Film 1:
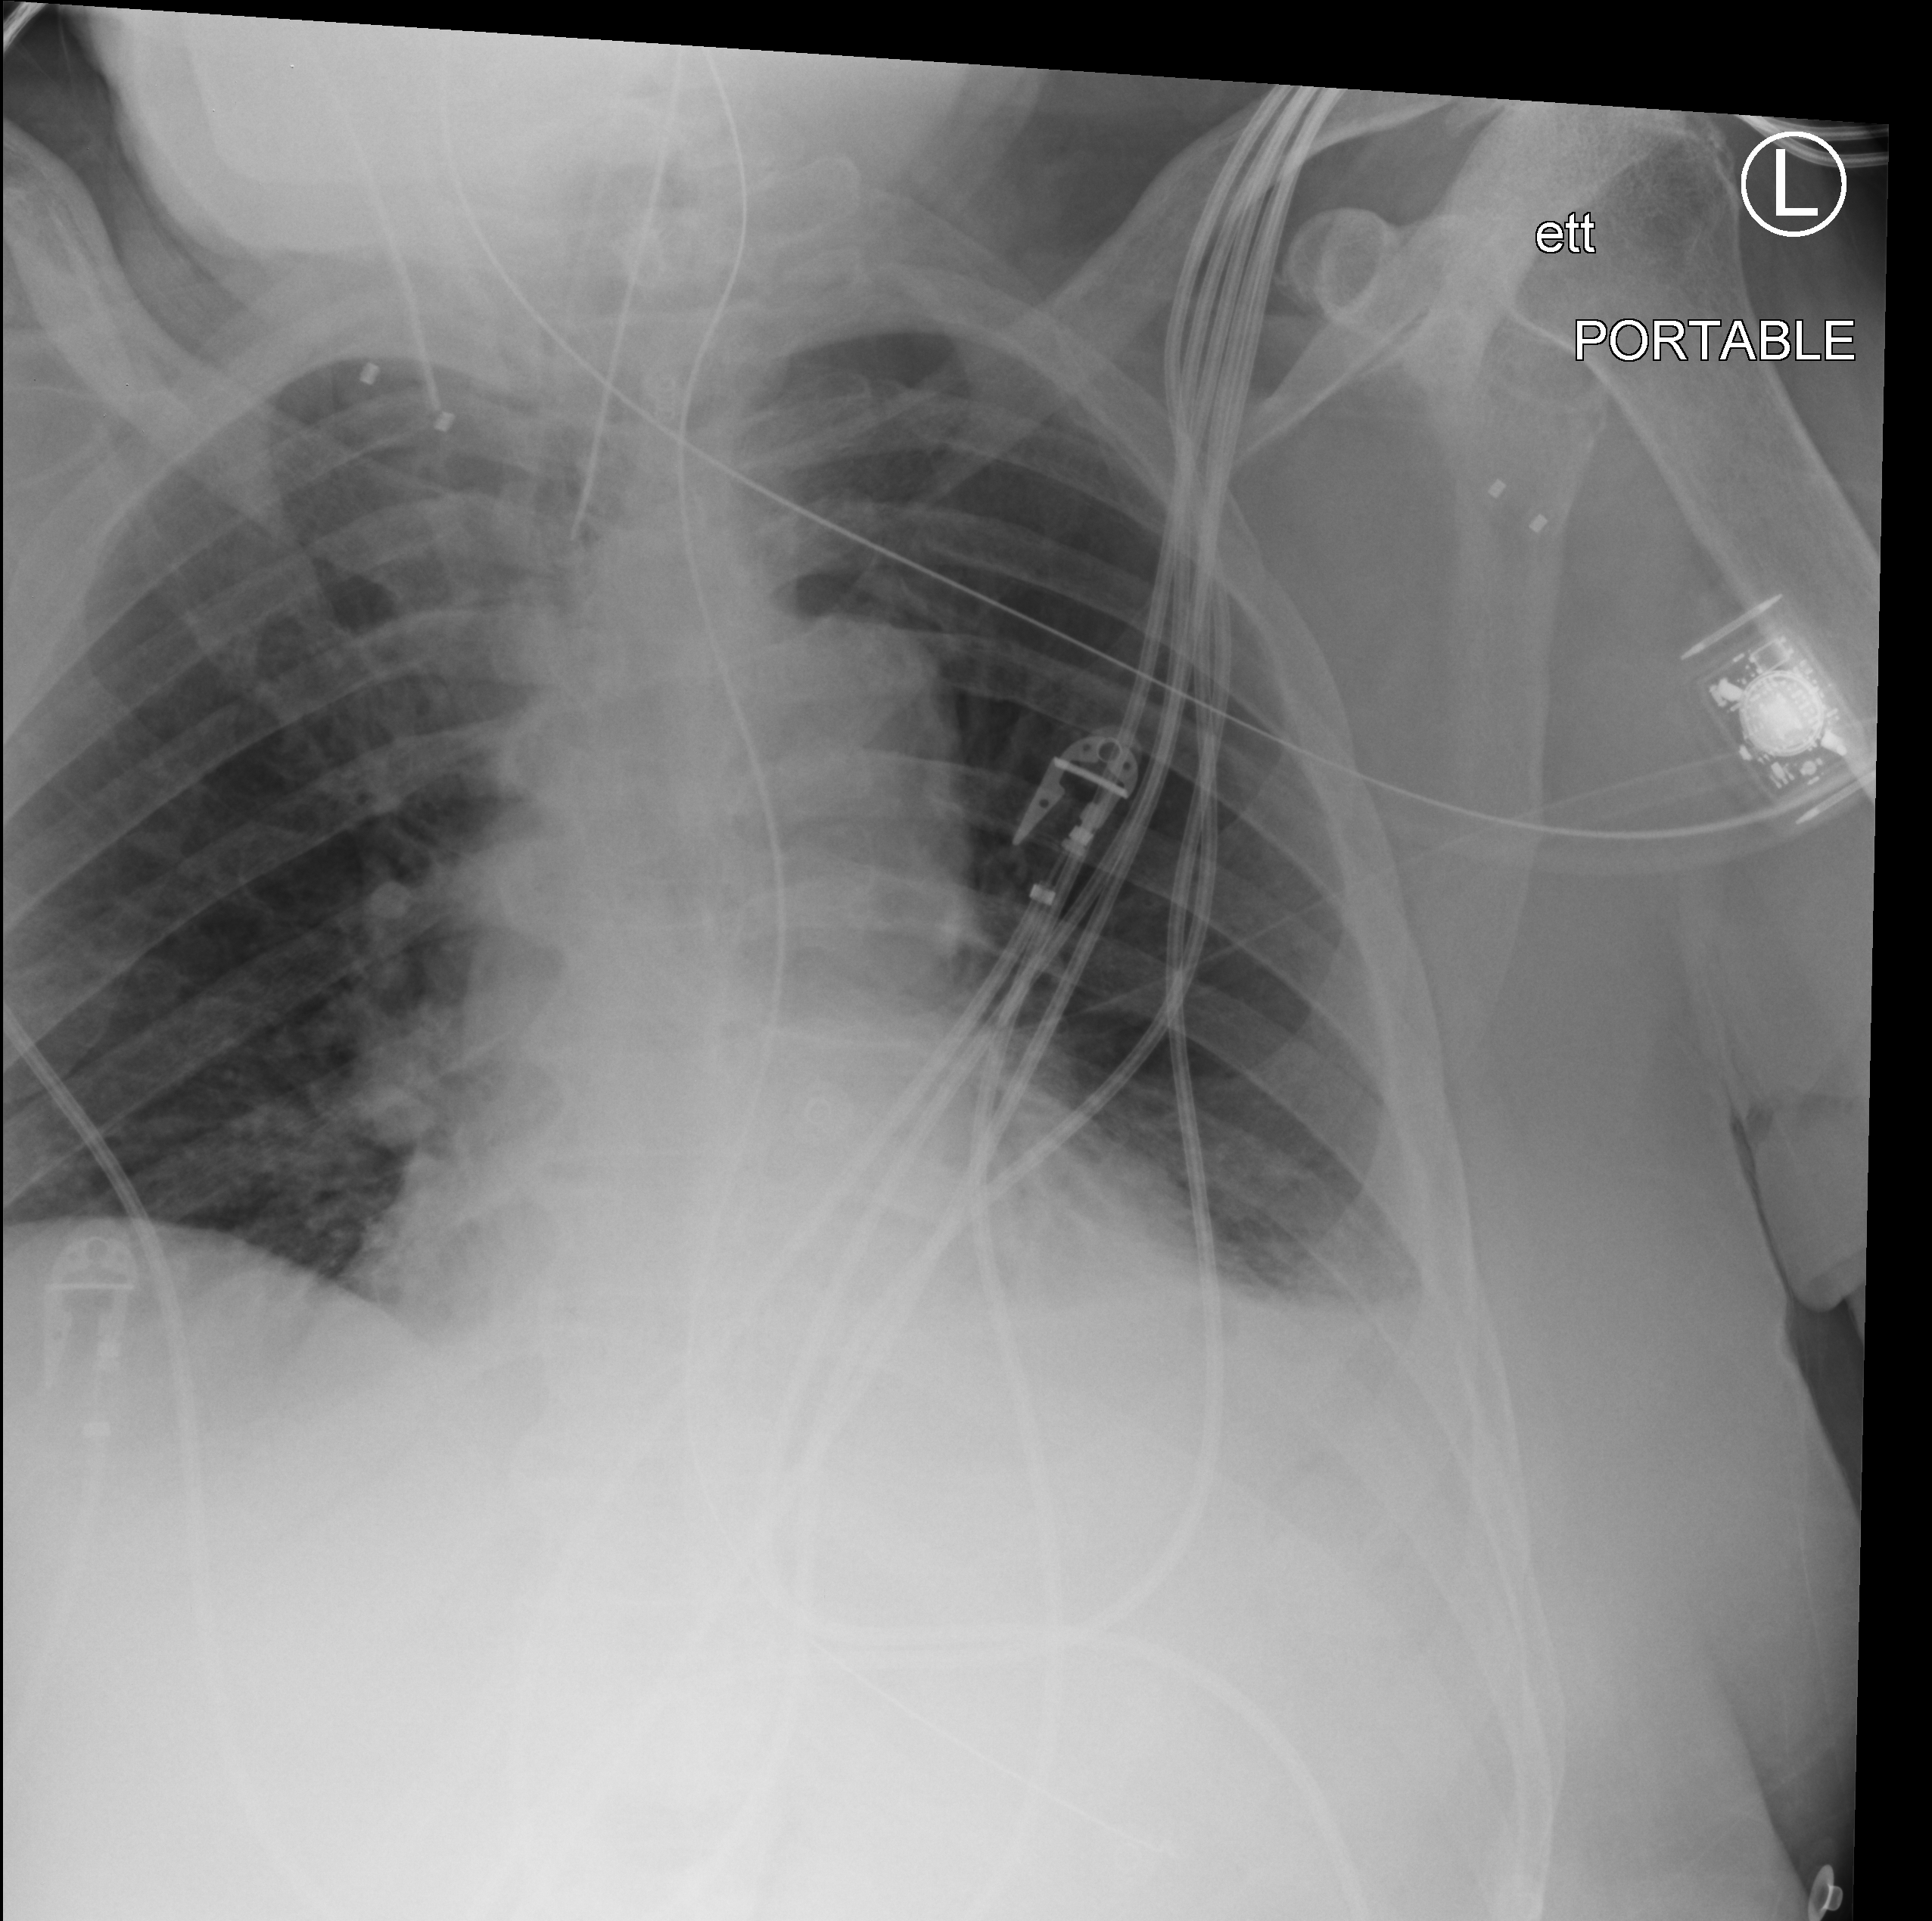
Chest X-ray, frontal view.
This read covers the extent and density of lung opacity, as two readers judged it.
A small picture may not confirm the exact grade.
Right lung: clear. Left lung: mixed opacity, mostly ground-glass, involving under 25%.
Note: small left pleural effusion with subjacent atelectasis.
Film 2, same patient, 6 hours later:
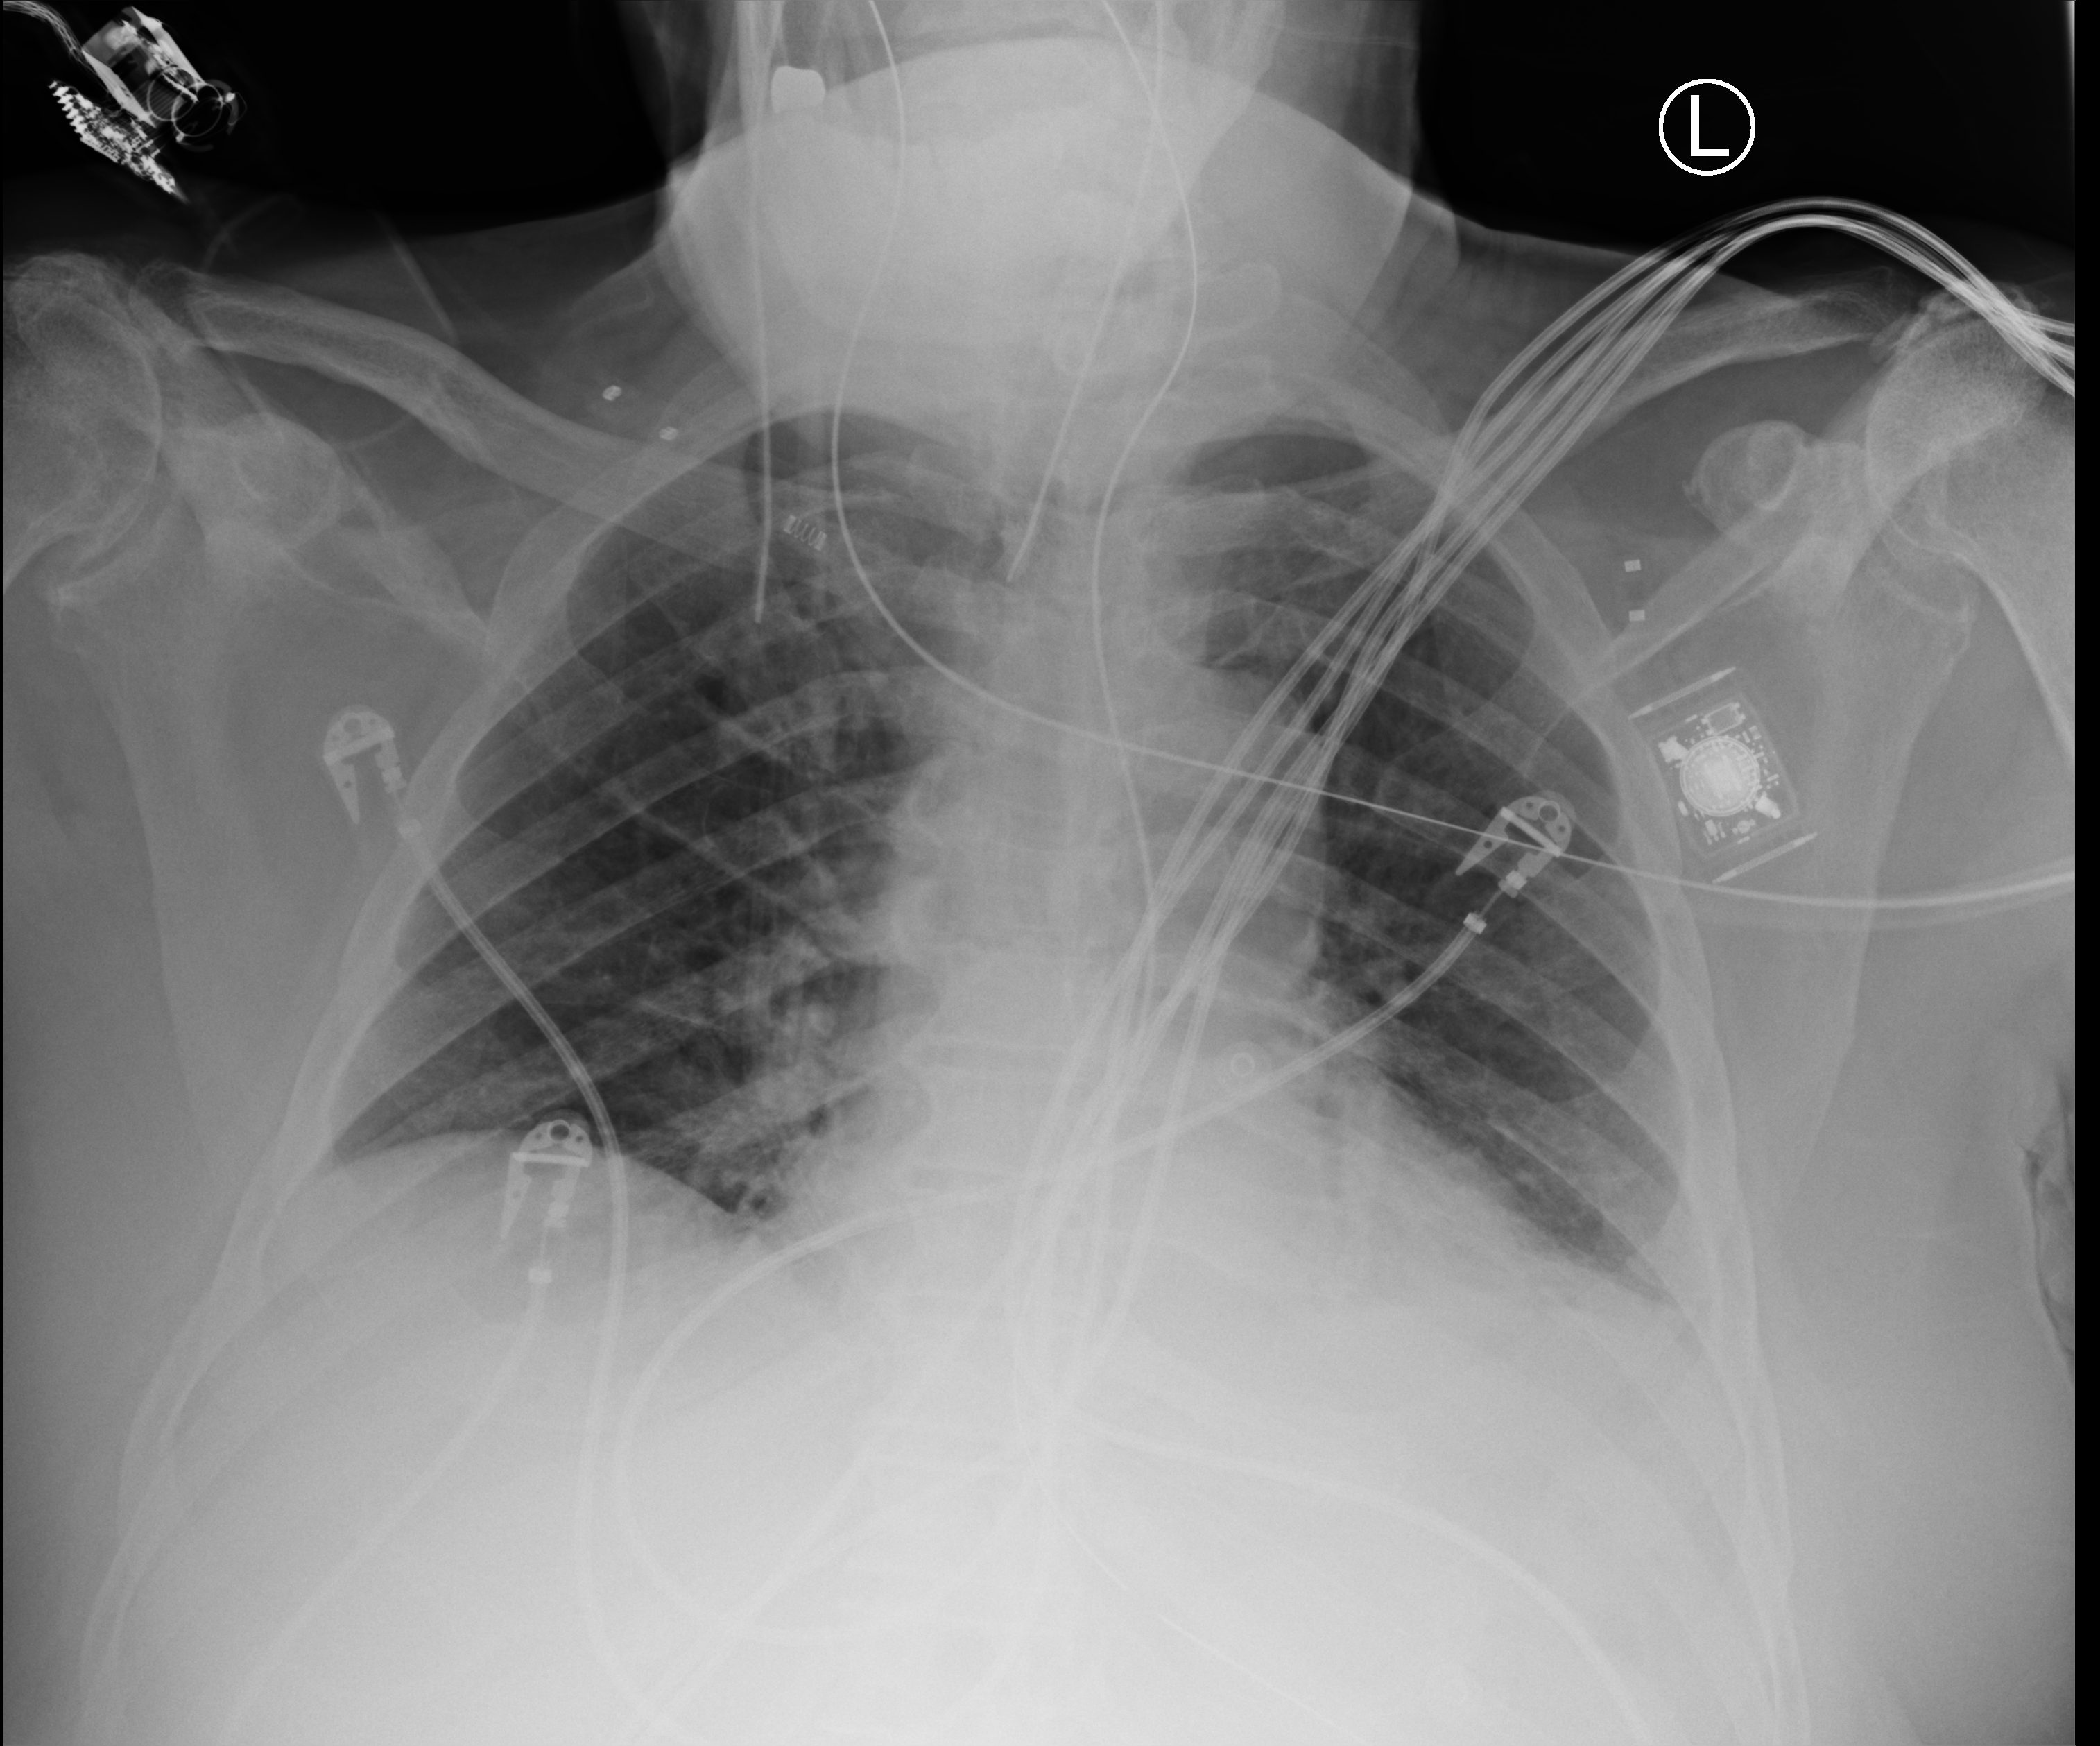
Right lung: clear. Left lung: mixed opacity, mostly ground-glass, involving under 25%.
Note: small left pleural effusion with subjacent atelectasis.
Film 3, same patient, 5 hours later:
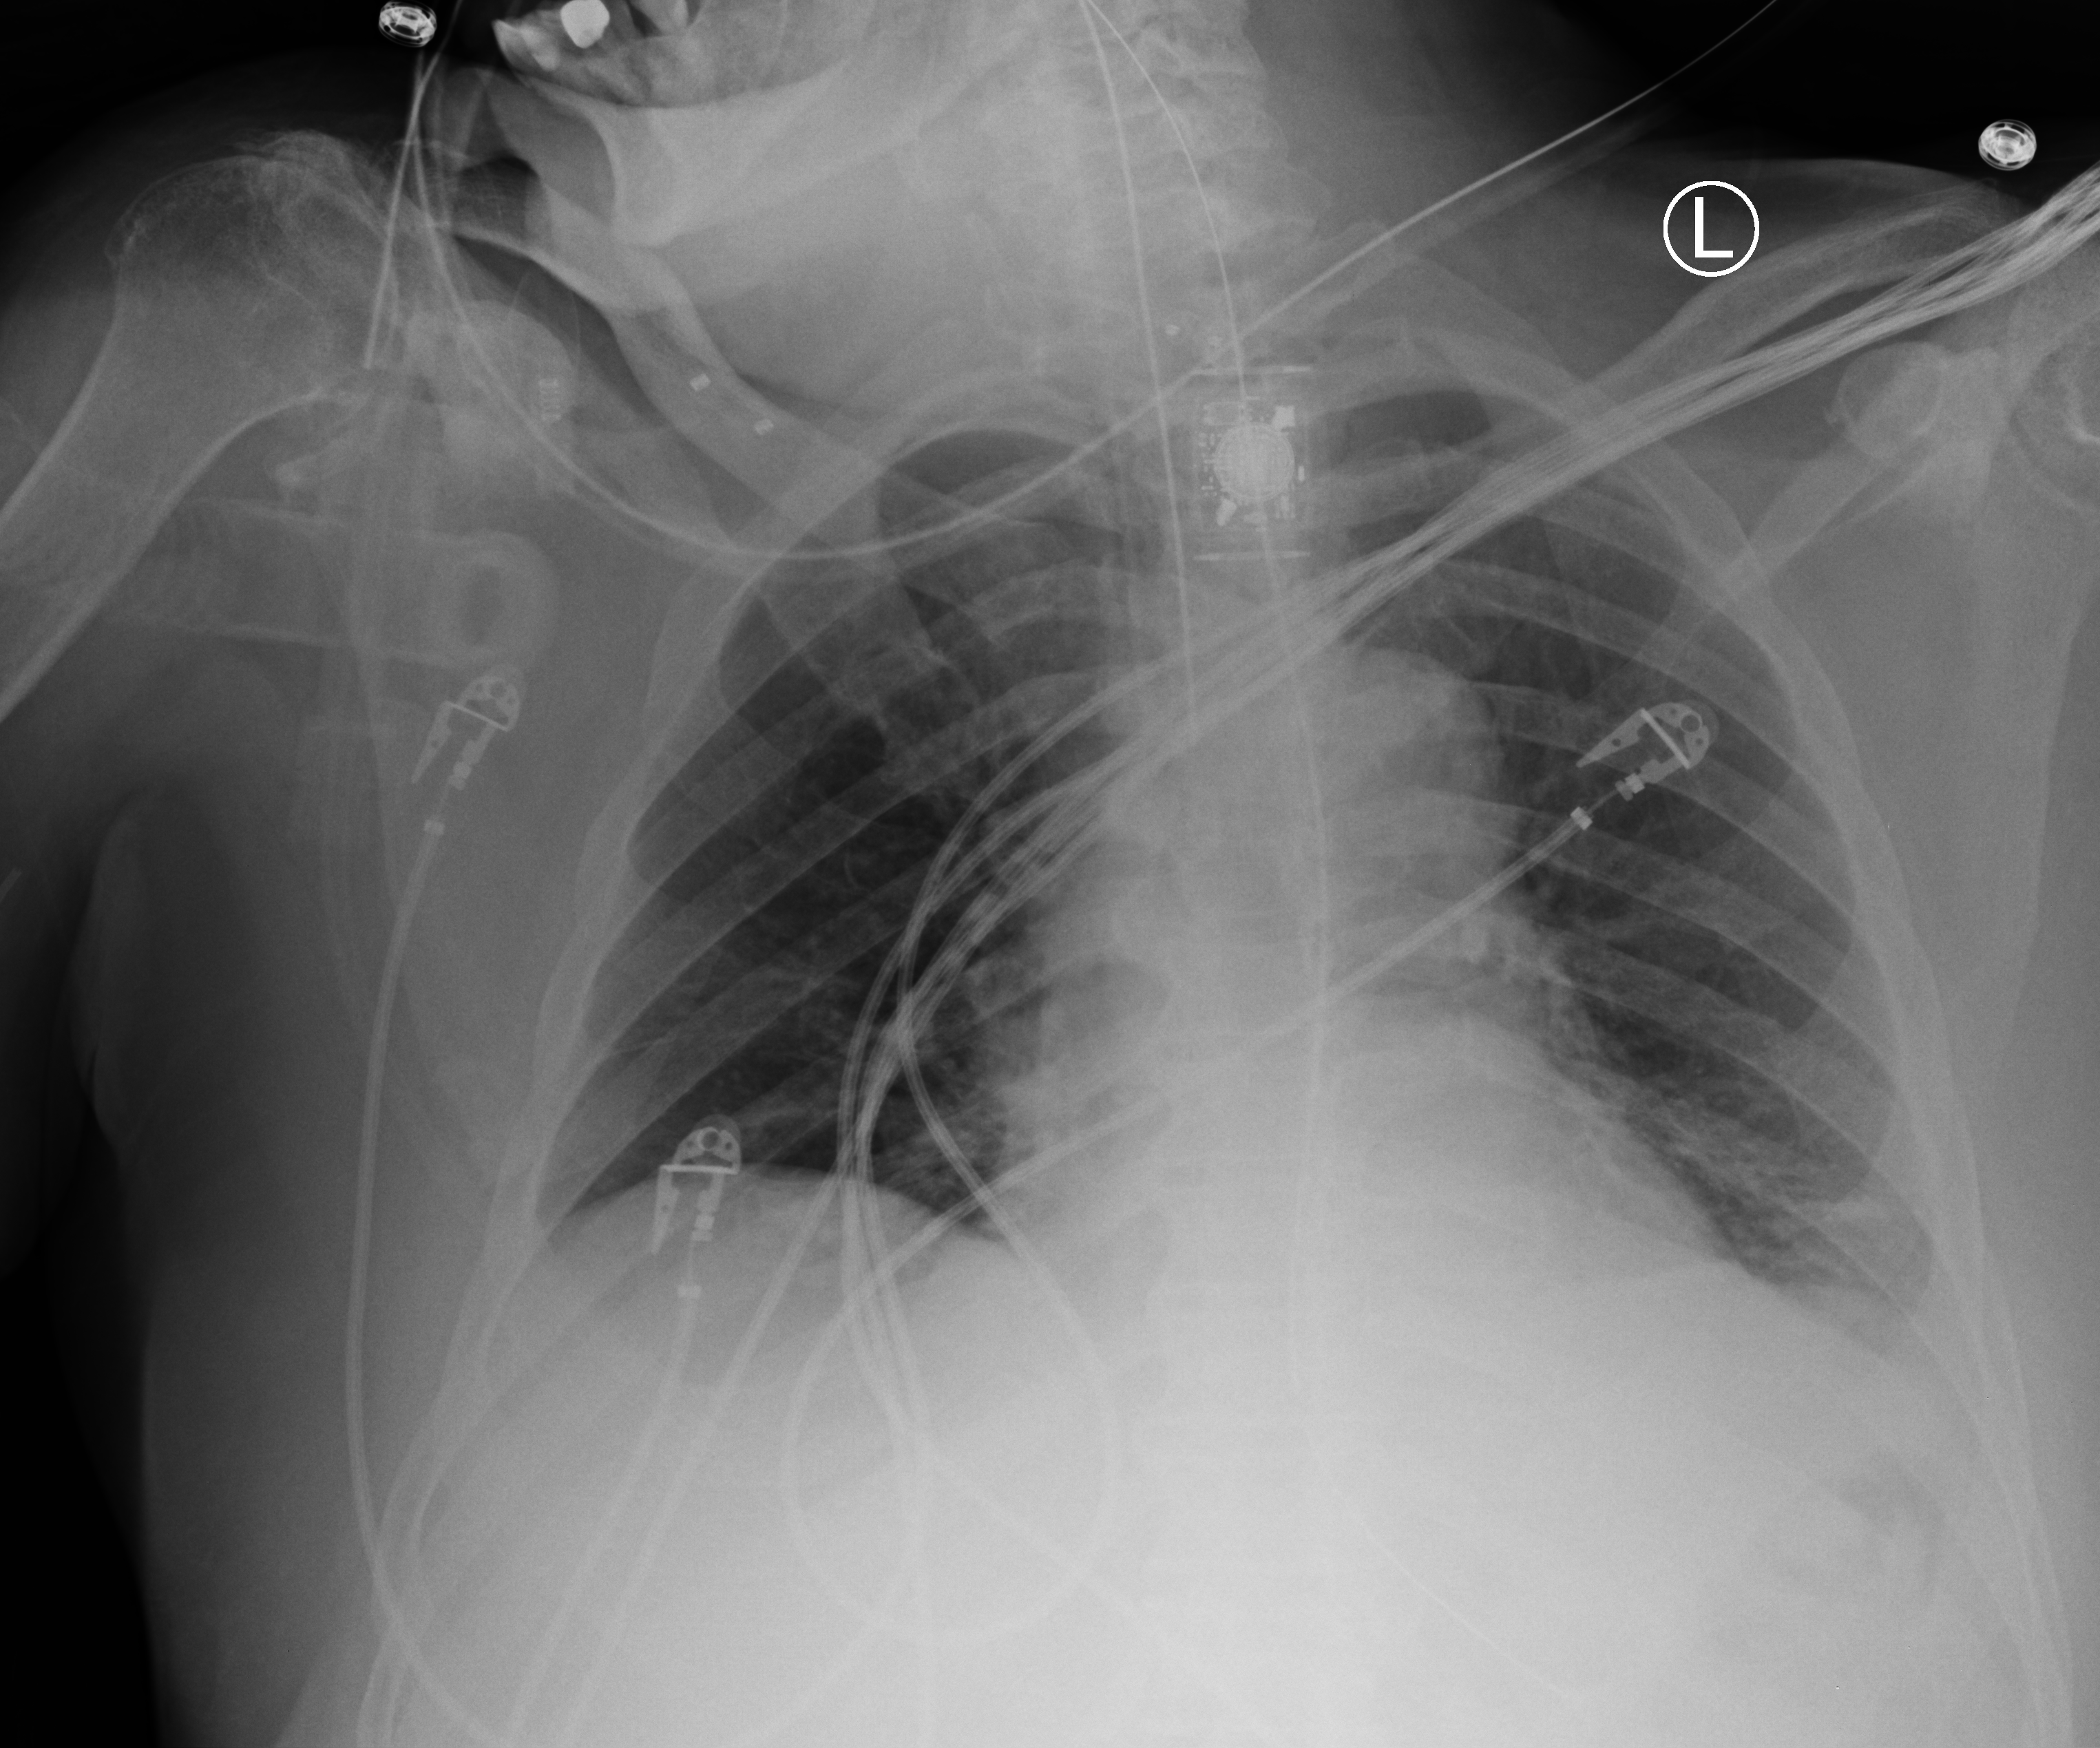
Right lung: clear. Left lung: ground-glass opacity, involving under 25%.
Mean total extent is 1 of 8 on both the first and the last film.